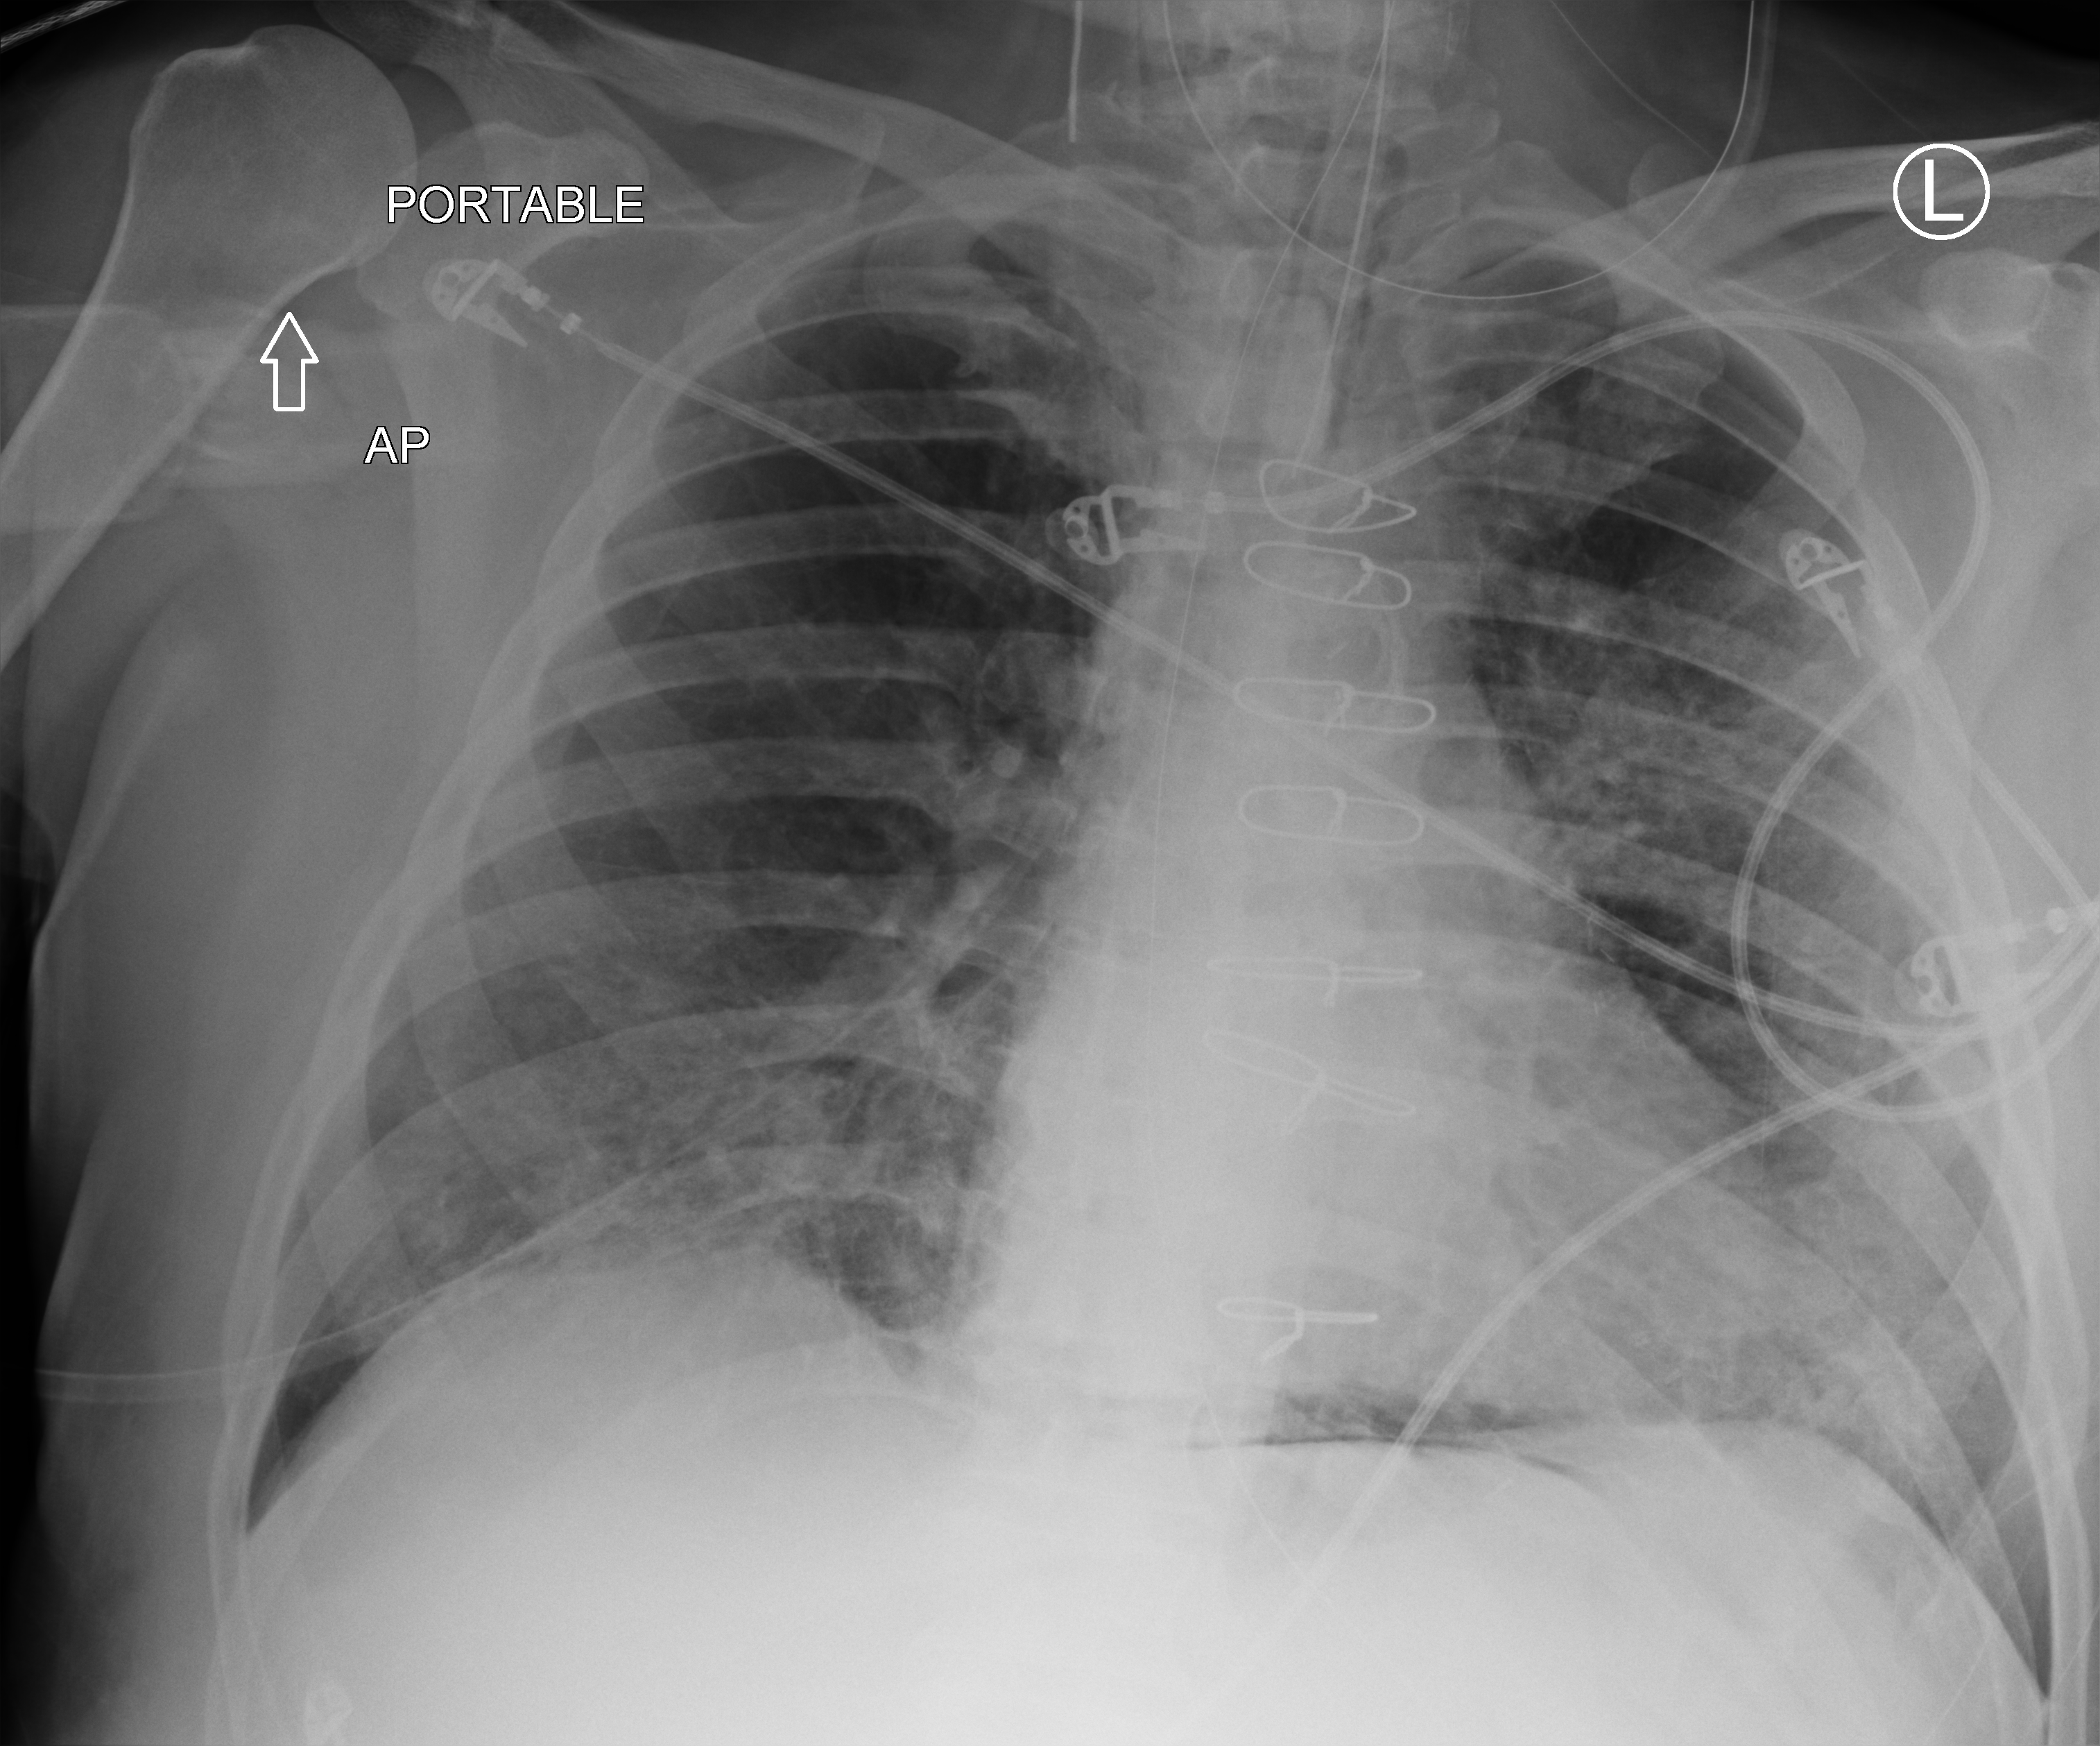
Frontal chest radiograph.
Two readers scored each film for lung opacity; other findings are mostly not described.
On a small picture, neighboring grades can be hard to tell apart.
Right lung: ground-glass opacity, involving 25–50%. Left lung: ground-glass opacity, involving 51–75%.